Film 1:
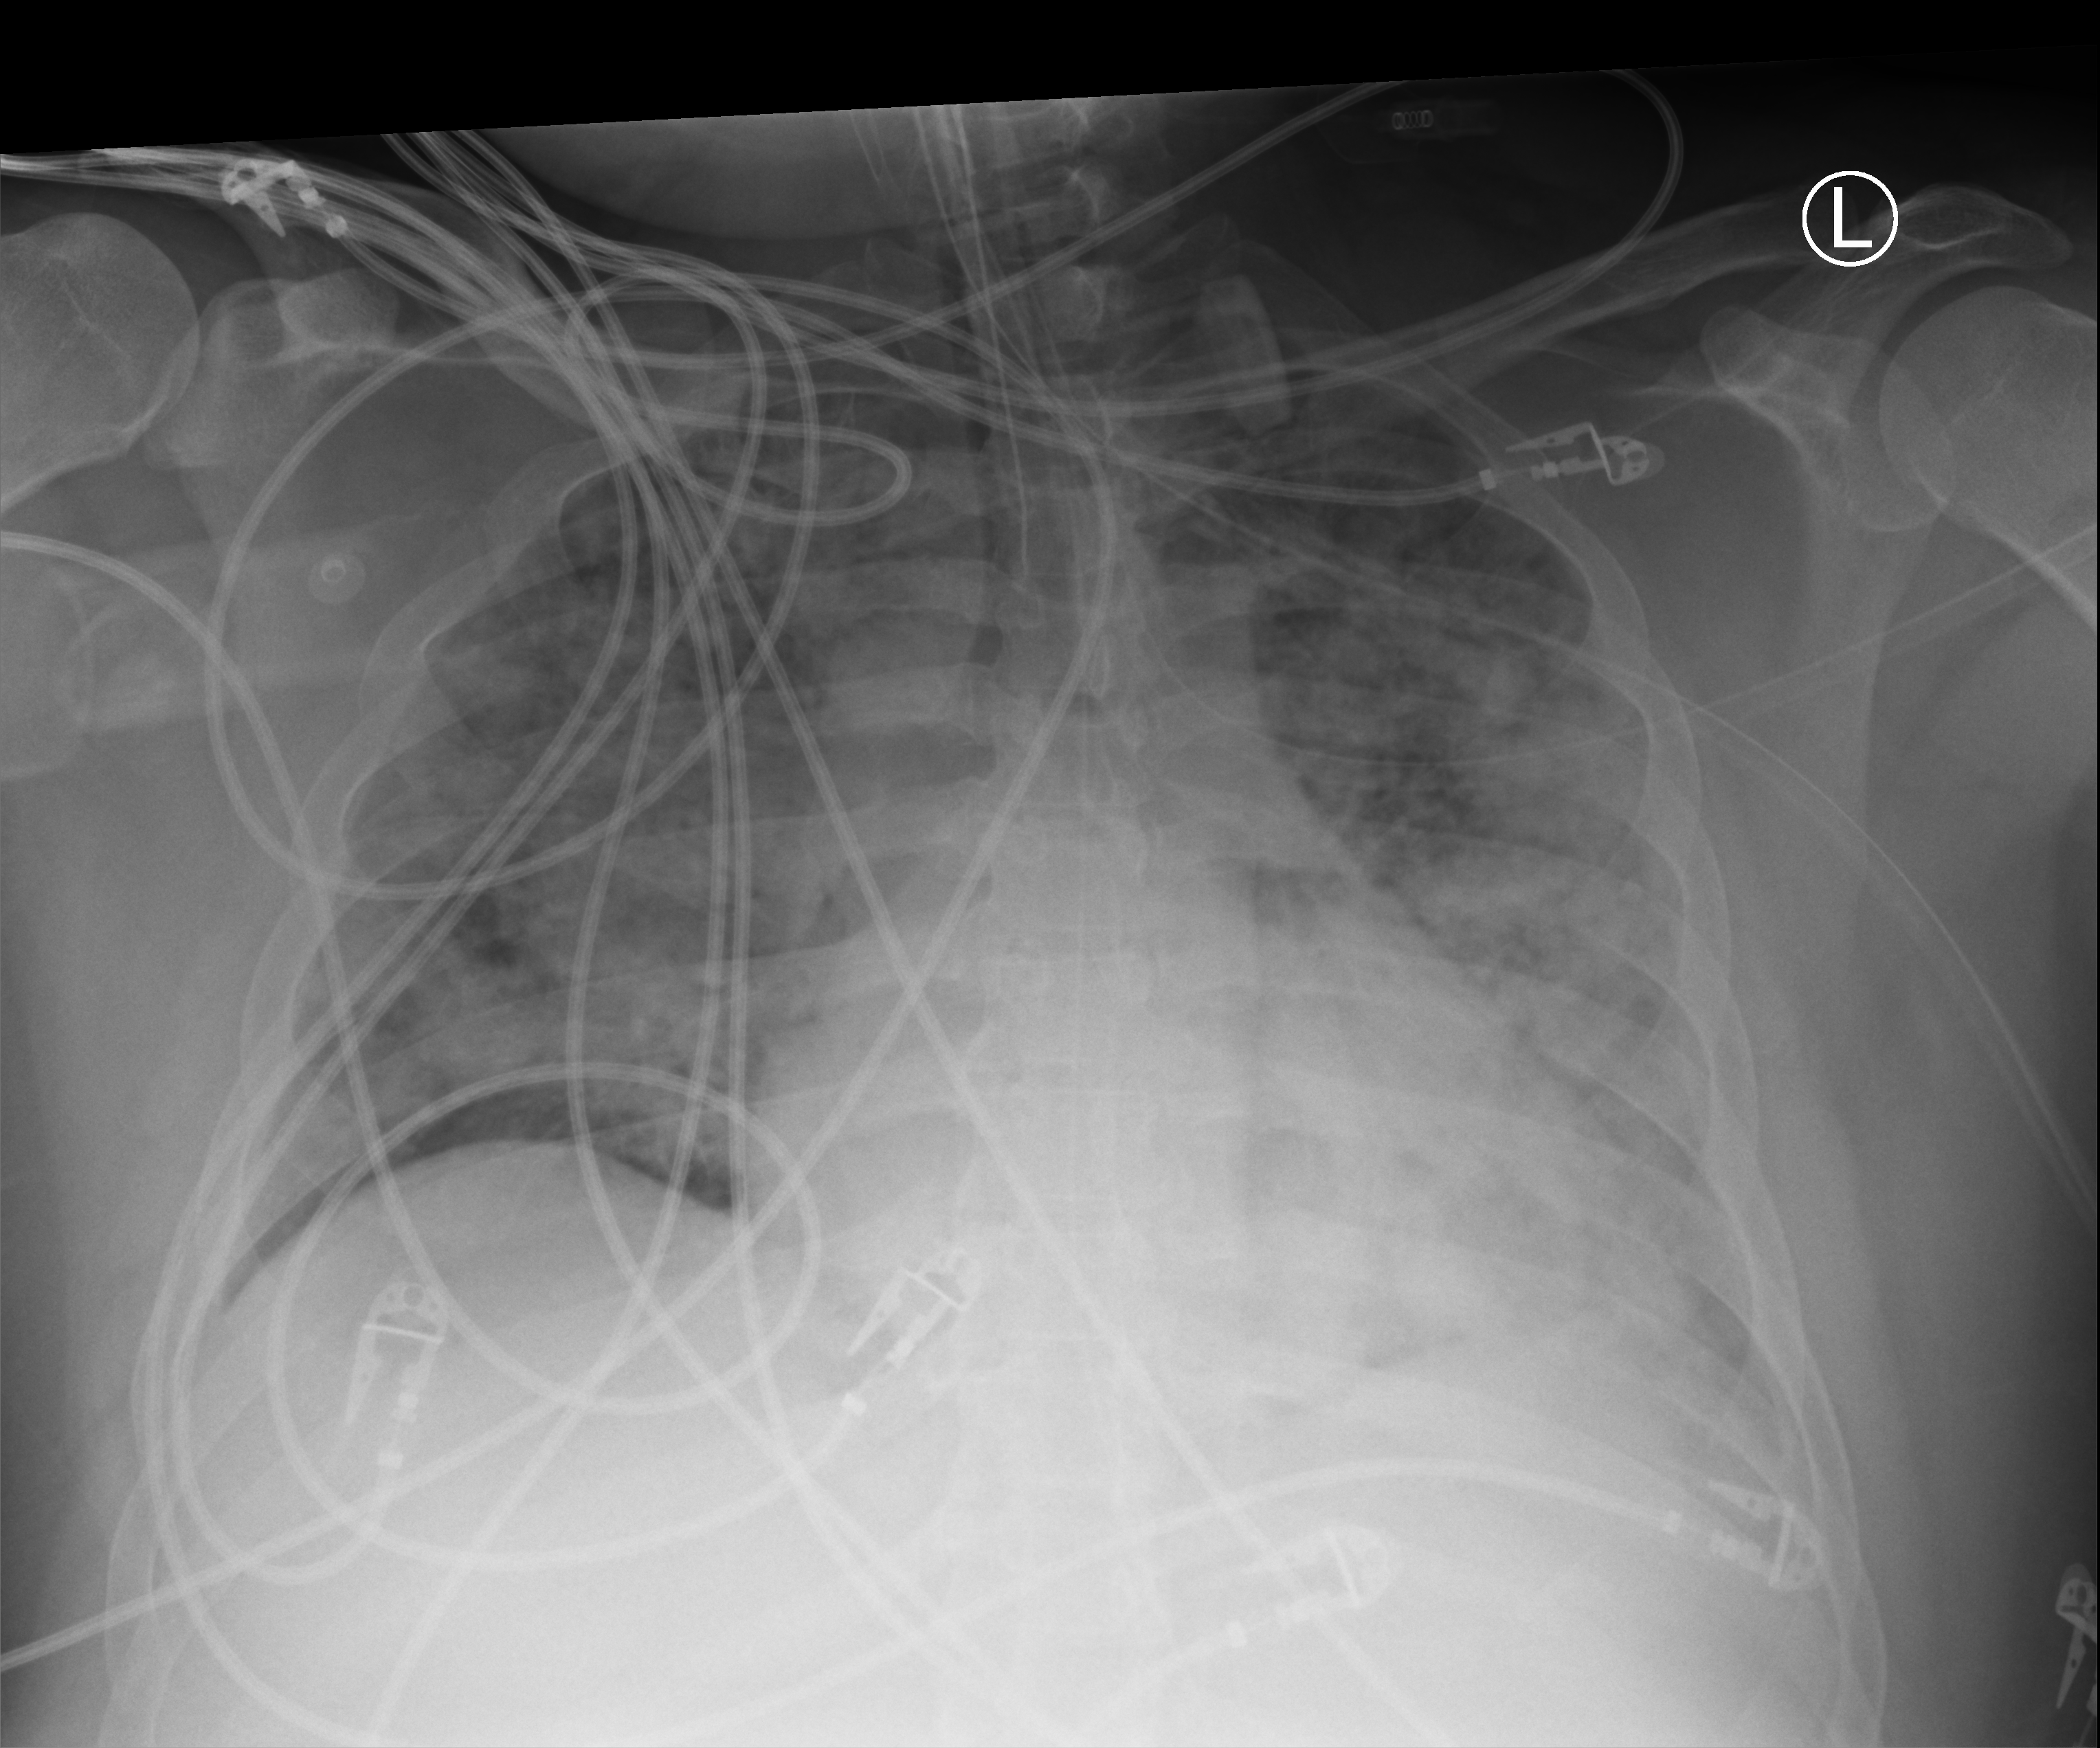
Frontal chest radiograph.
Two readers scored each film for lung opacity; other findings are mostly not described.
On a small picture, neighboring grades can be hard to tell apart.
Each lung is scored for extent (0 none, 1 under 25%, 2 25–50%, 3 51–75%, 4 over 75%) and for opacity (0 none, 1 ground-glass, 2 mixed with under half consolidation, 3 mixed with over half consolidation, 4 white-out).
Reader 1: extent right 4, left 4 (total 8); opacity right 3, left 4 (total 7).
Reader 2: extent right 4, left 4 (total 8); opacity right 3, left 4 (total 7).
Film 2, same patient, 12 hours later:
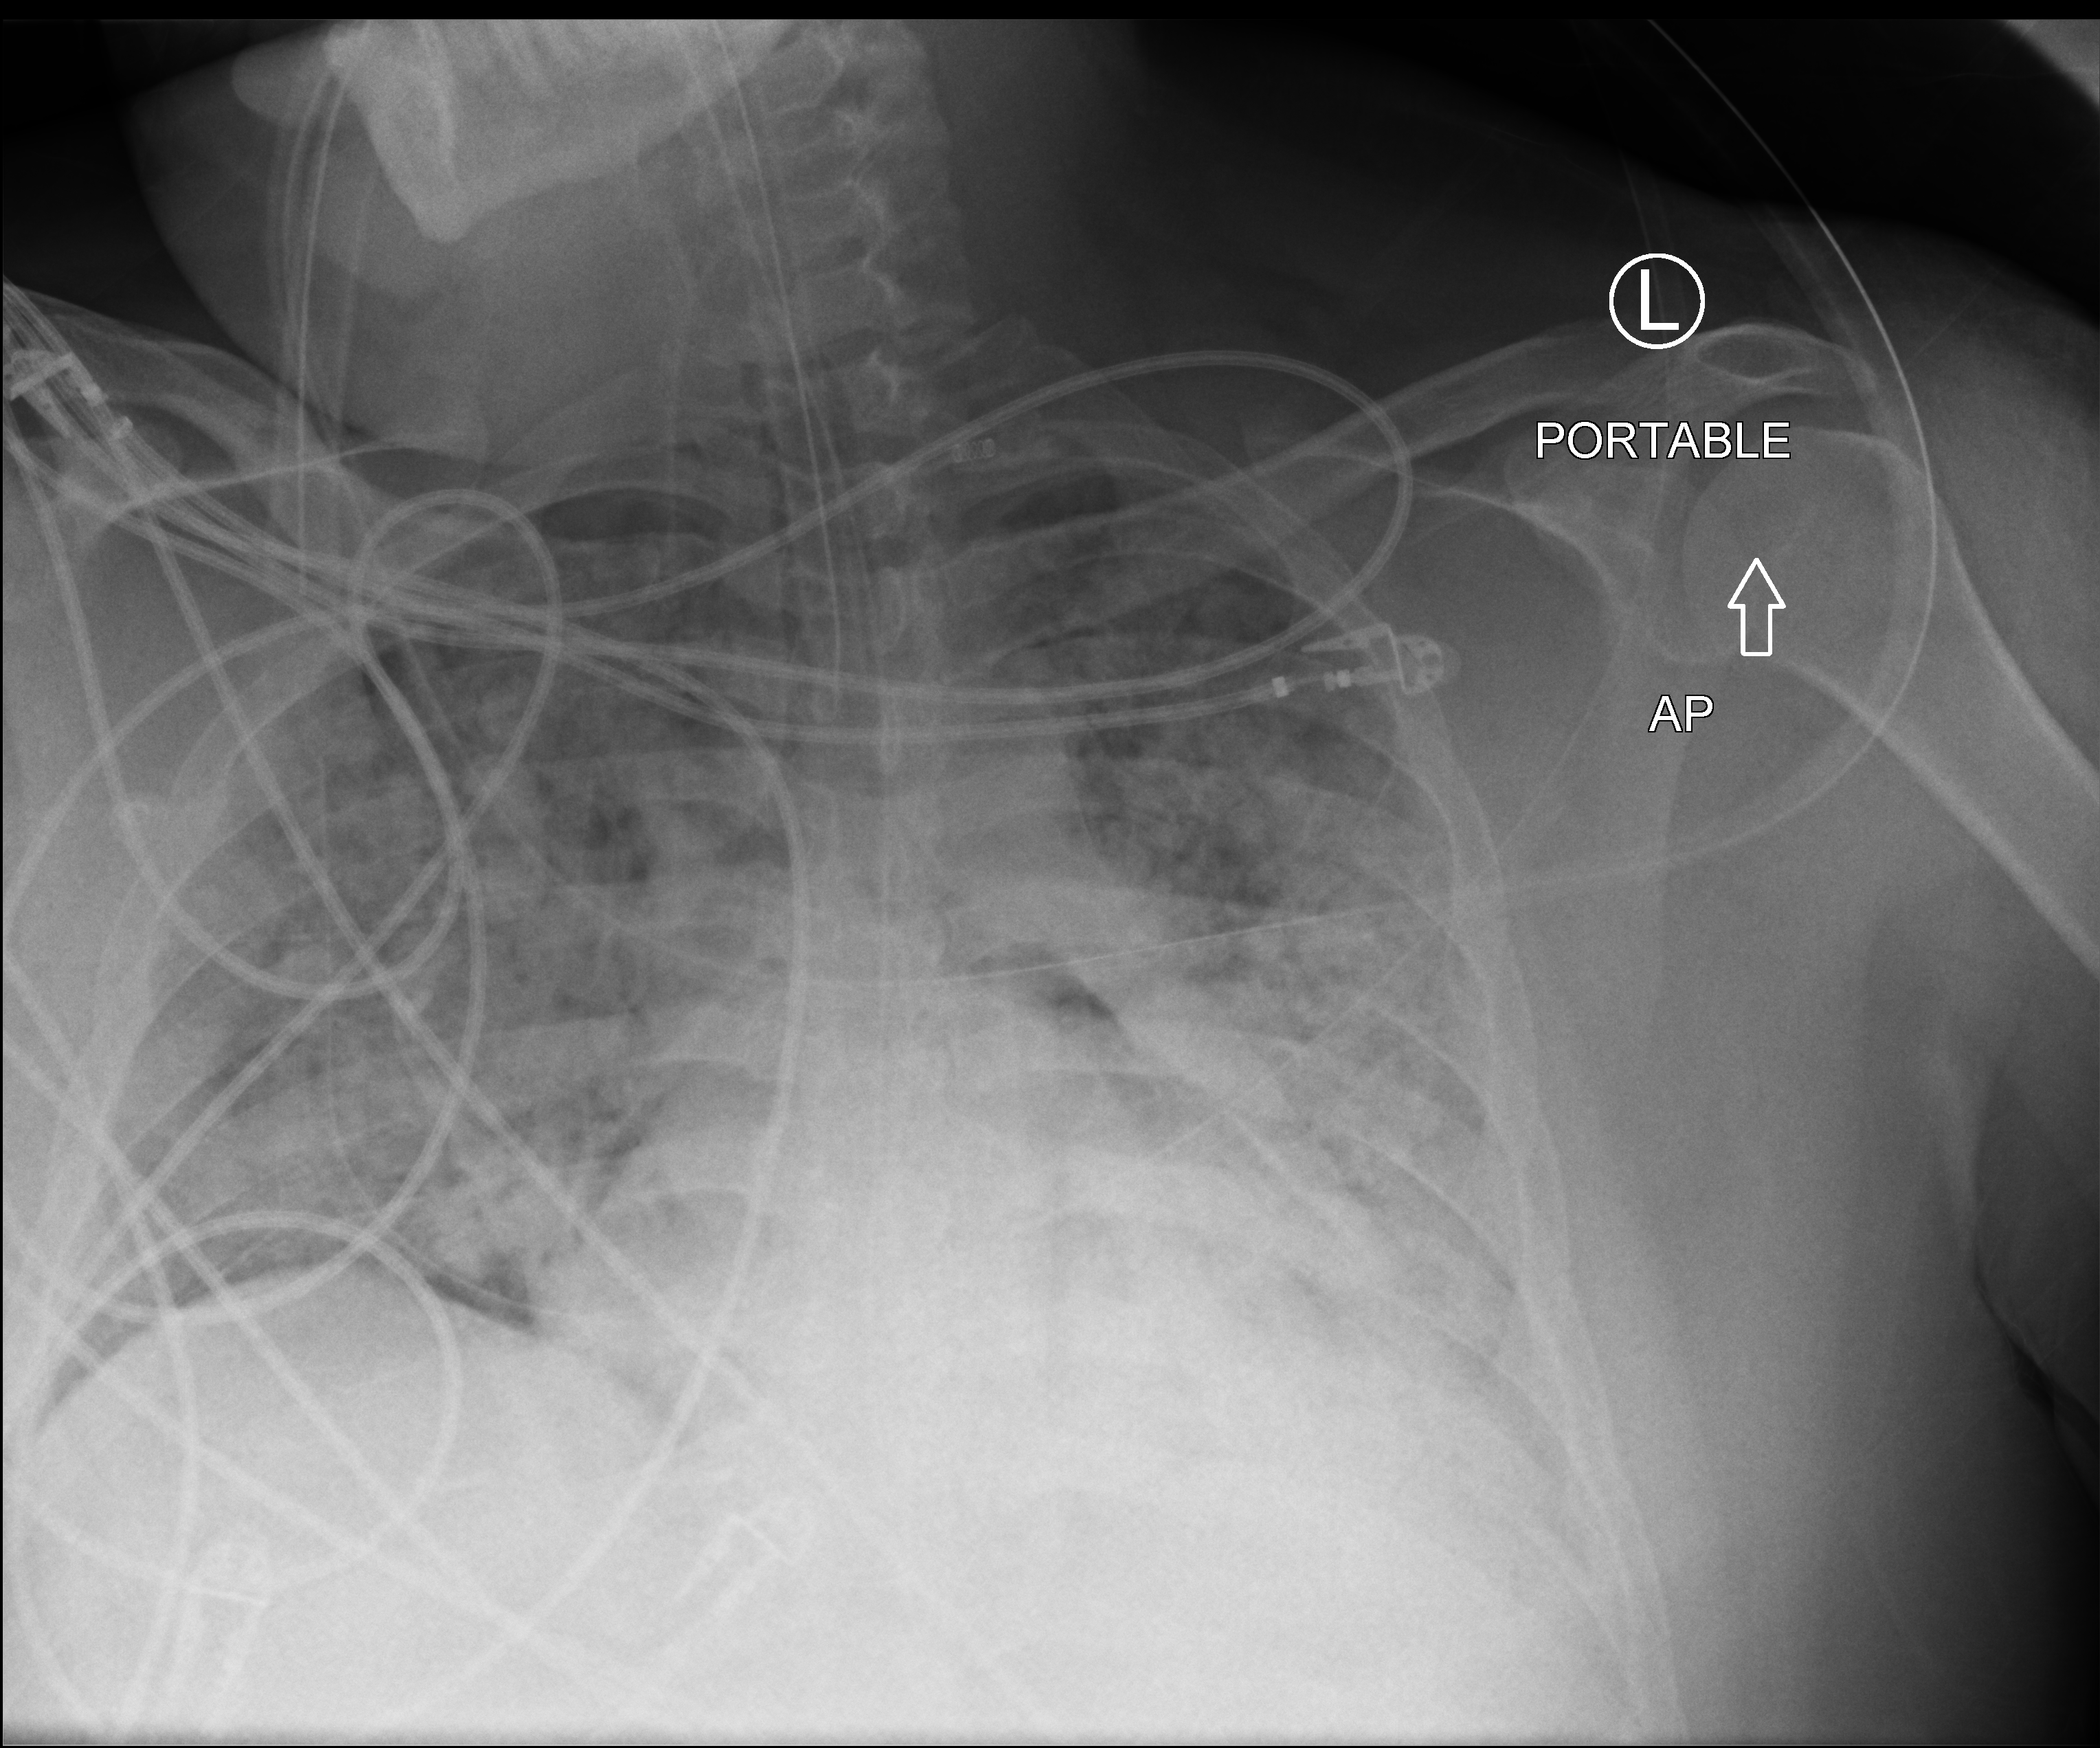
Reader 1: extent right 4, left 4 (total 8); opacity right 4, left 4 (total 8).
Reader 2: extent right 4, left 4 (total 8); opacity right 4, left 4 (total 8).
Mean total extent is 8 of 8 on both the first and the last film.